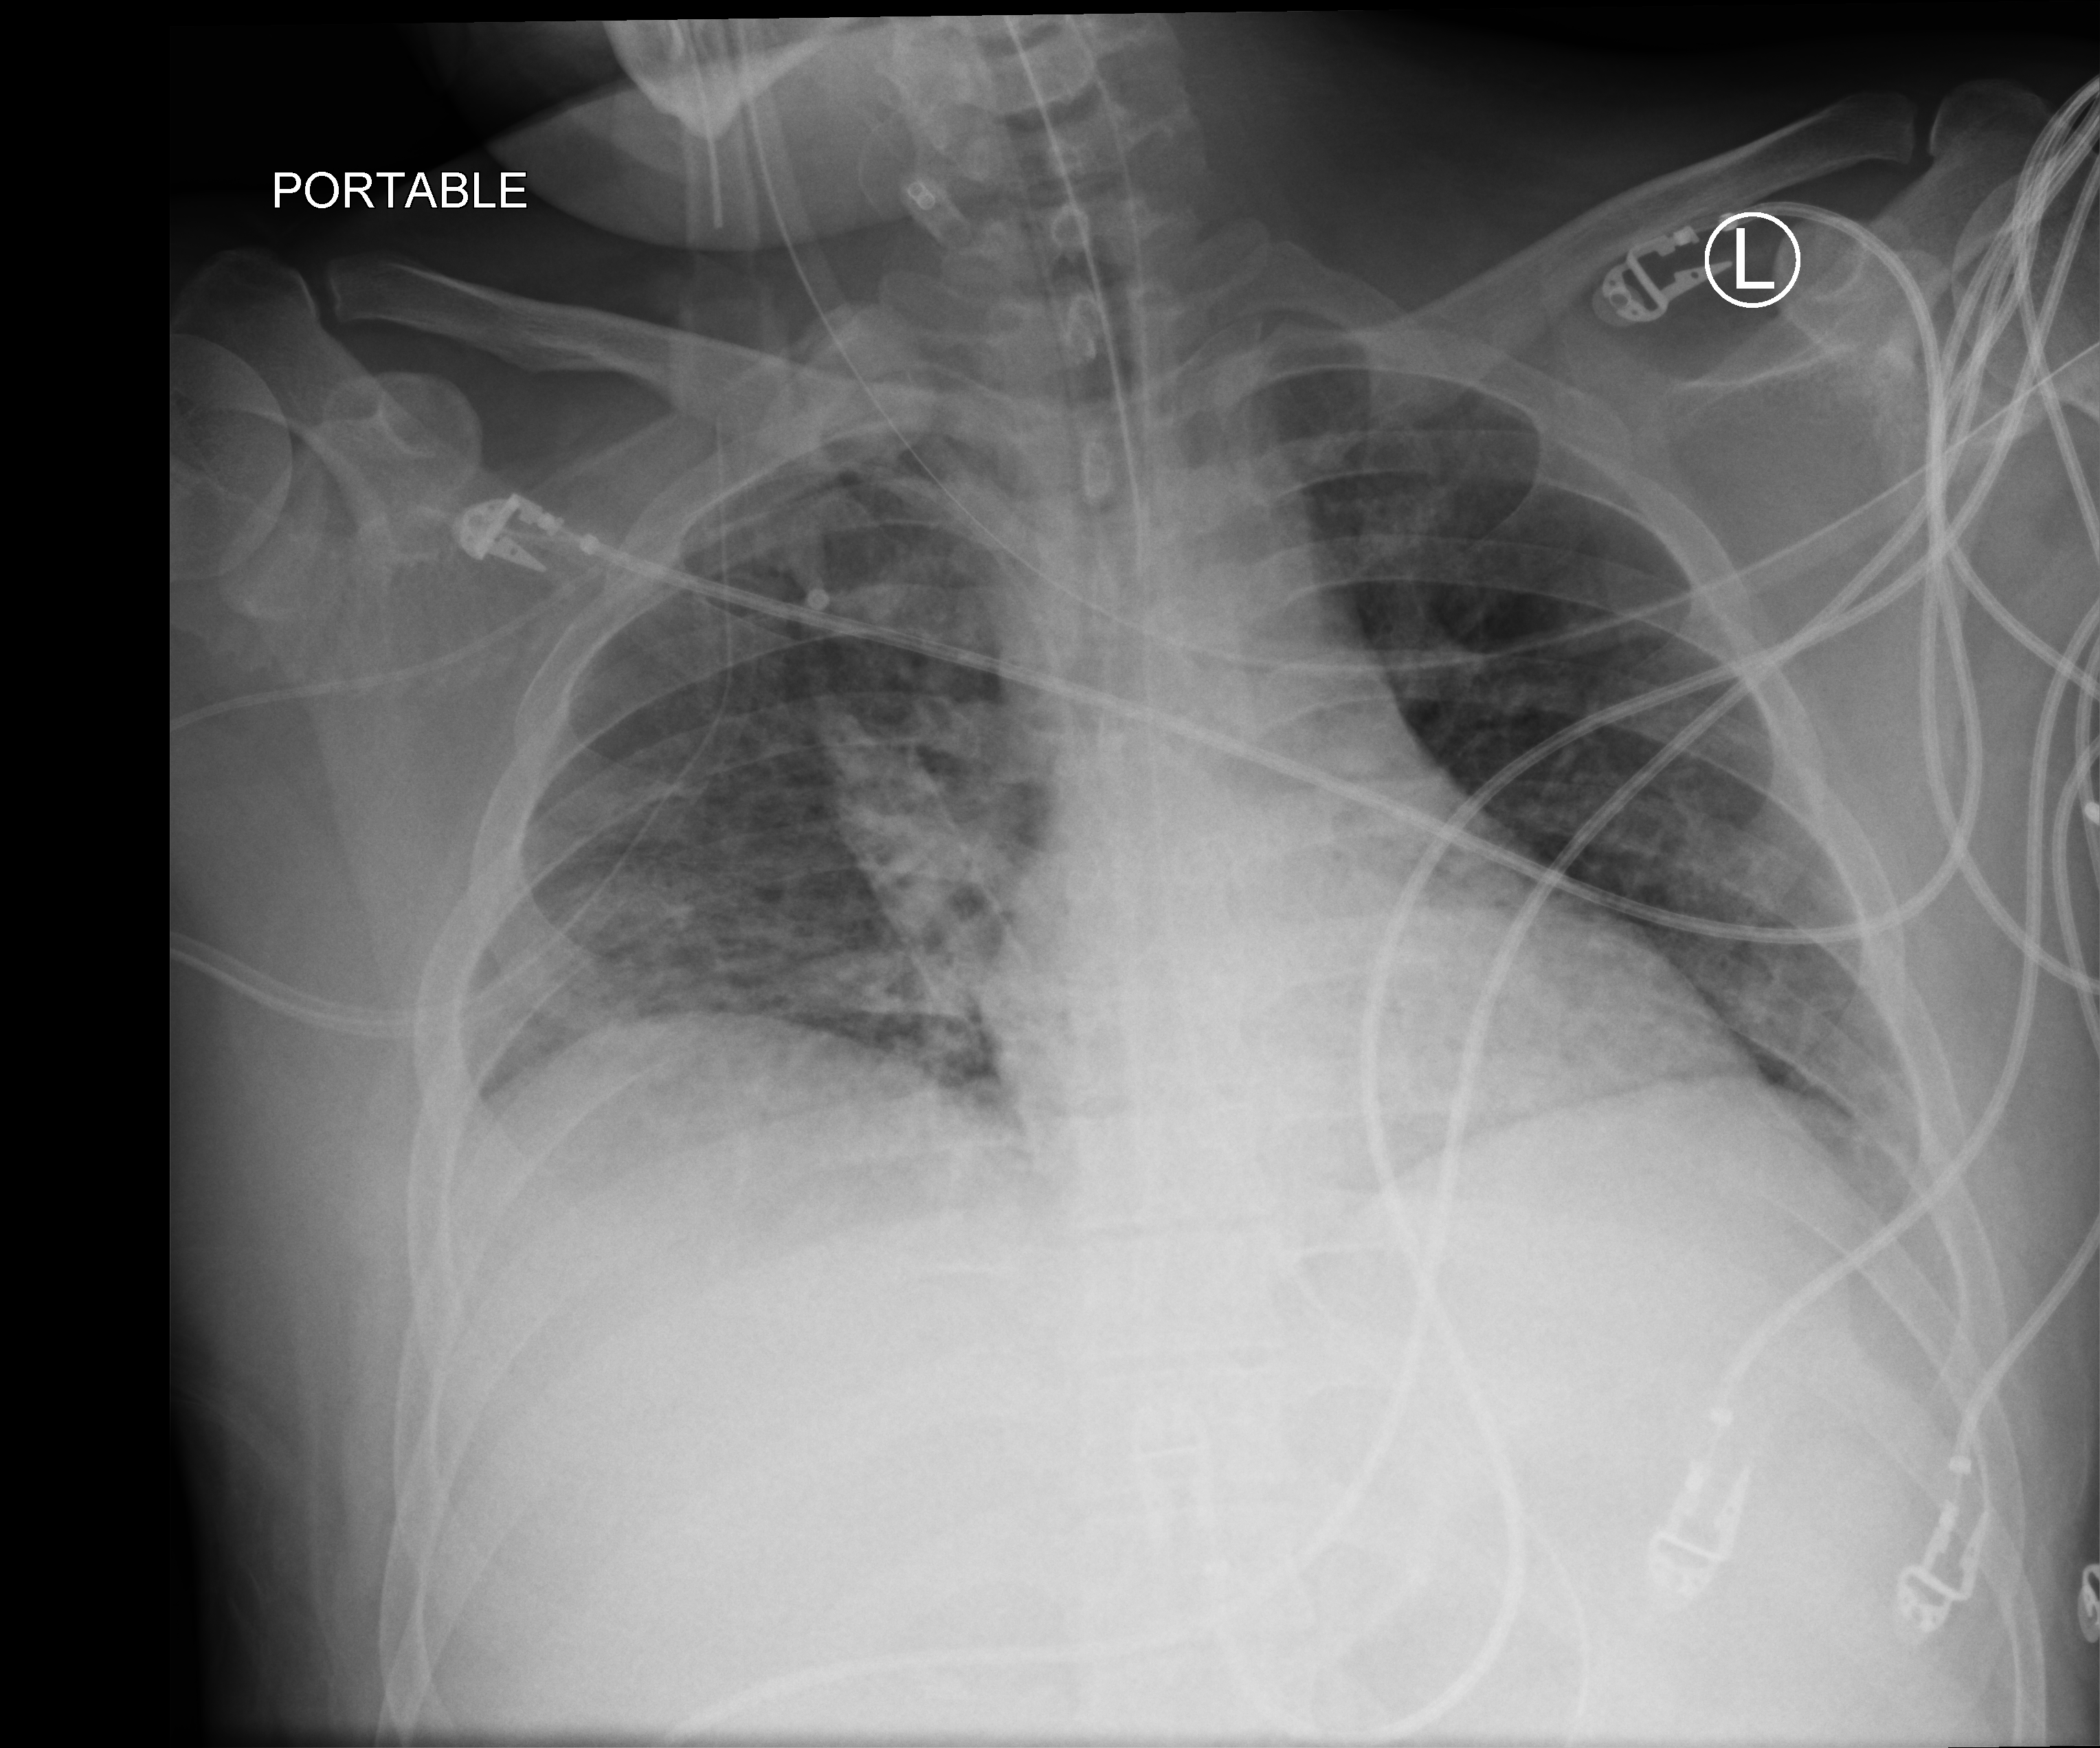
Frontal chest film.
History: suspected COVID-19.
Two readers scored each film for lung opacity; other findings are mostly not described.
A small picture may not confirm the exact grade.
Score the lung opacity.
Right lung: one reader saw mixed opacity, mostly ground-glass, involving 25–50%; the other saw mixed opacity, mostly consolidation, involving 51–75%. Left lung: one reader saw ground-glass opacity, involving 25–50%; the other saw mixed opacity, mostly ground-glass, involving 25–50%.